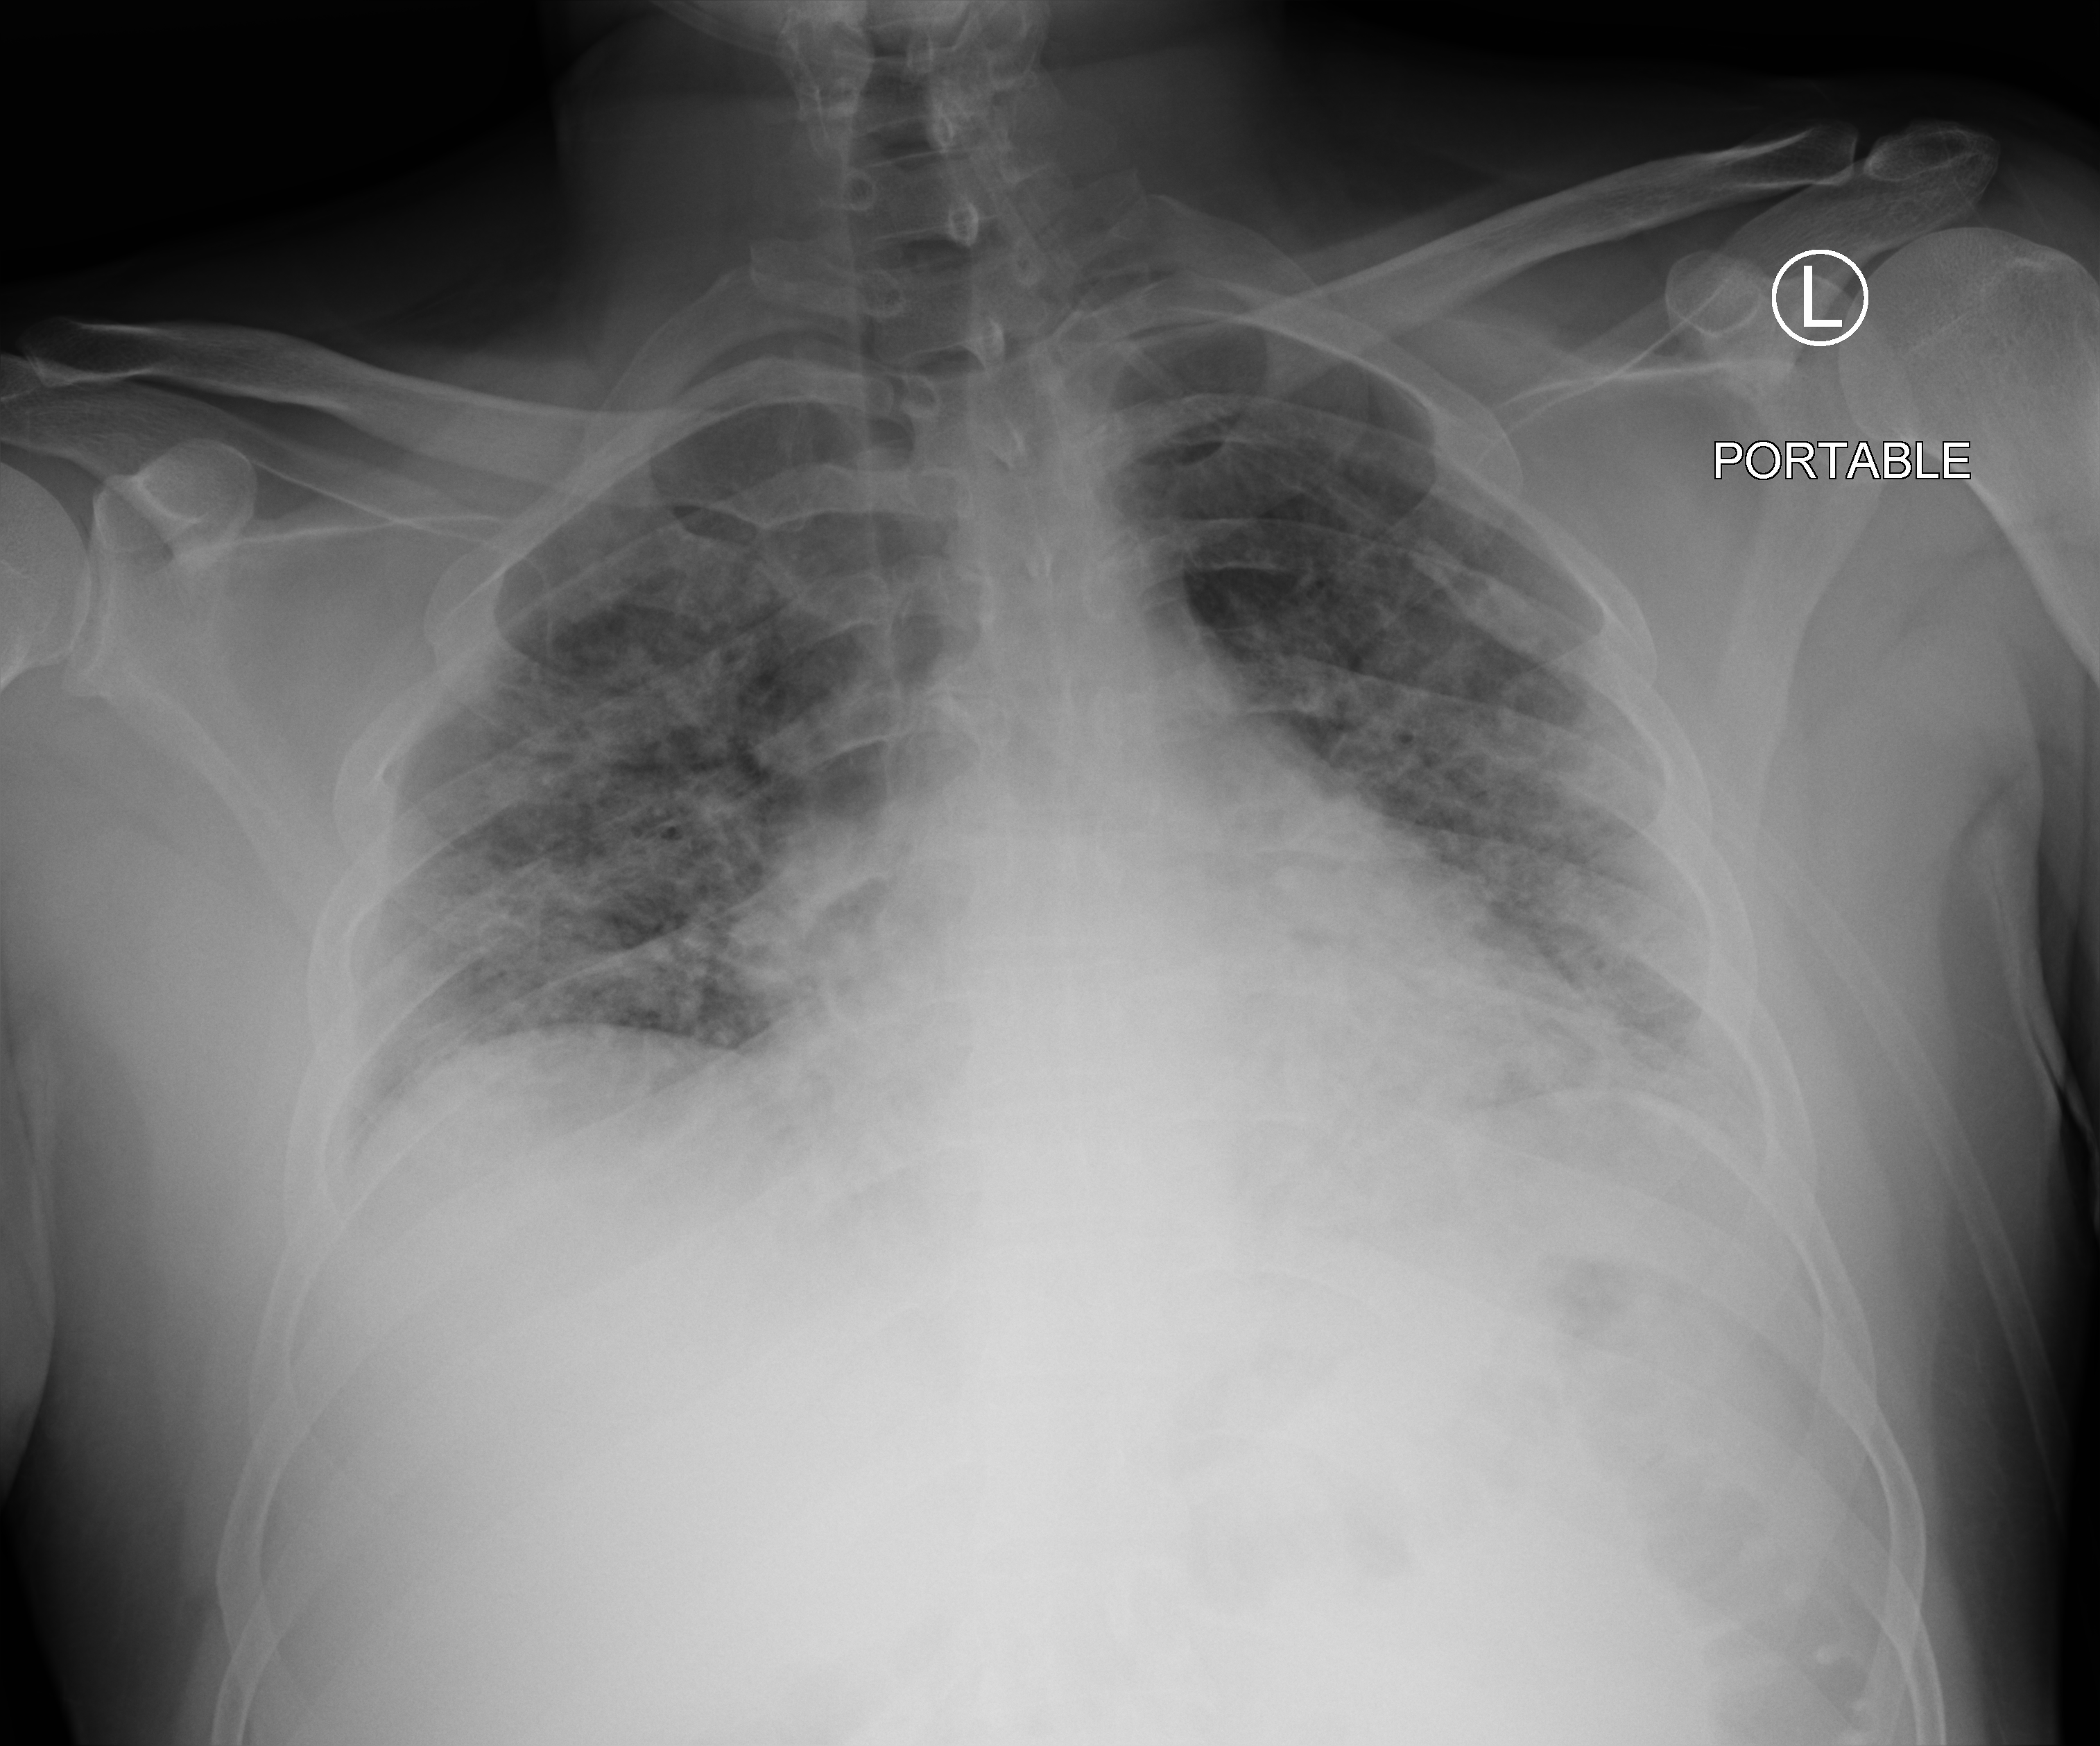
Frontal chest film.
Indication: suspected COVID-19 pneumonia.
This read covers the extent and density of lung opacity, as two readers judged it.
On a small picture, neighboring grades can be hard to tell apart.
Right lung: mixed opacity, mostly ground-glass, involving over 75%. Left lung: mixed opacity, mostly ground-glass, involving 51–100% (readers differ).